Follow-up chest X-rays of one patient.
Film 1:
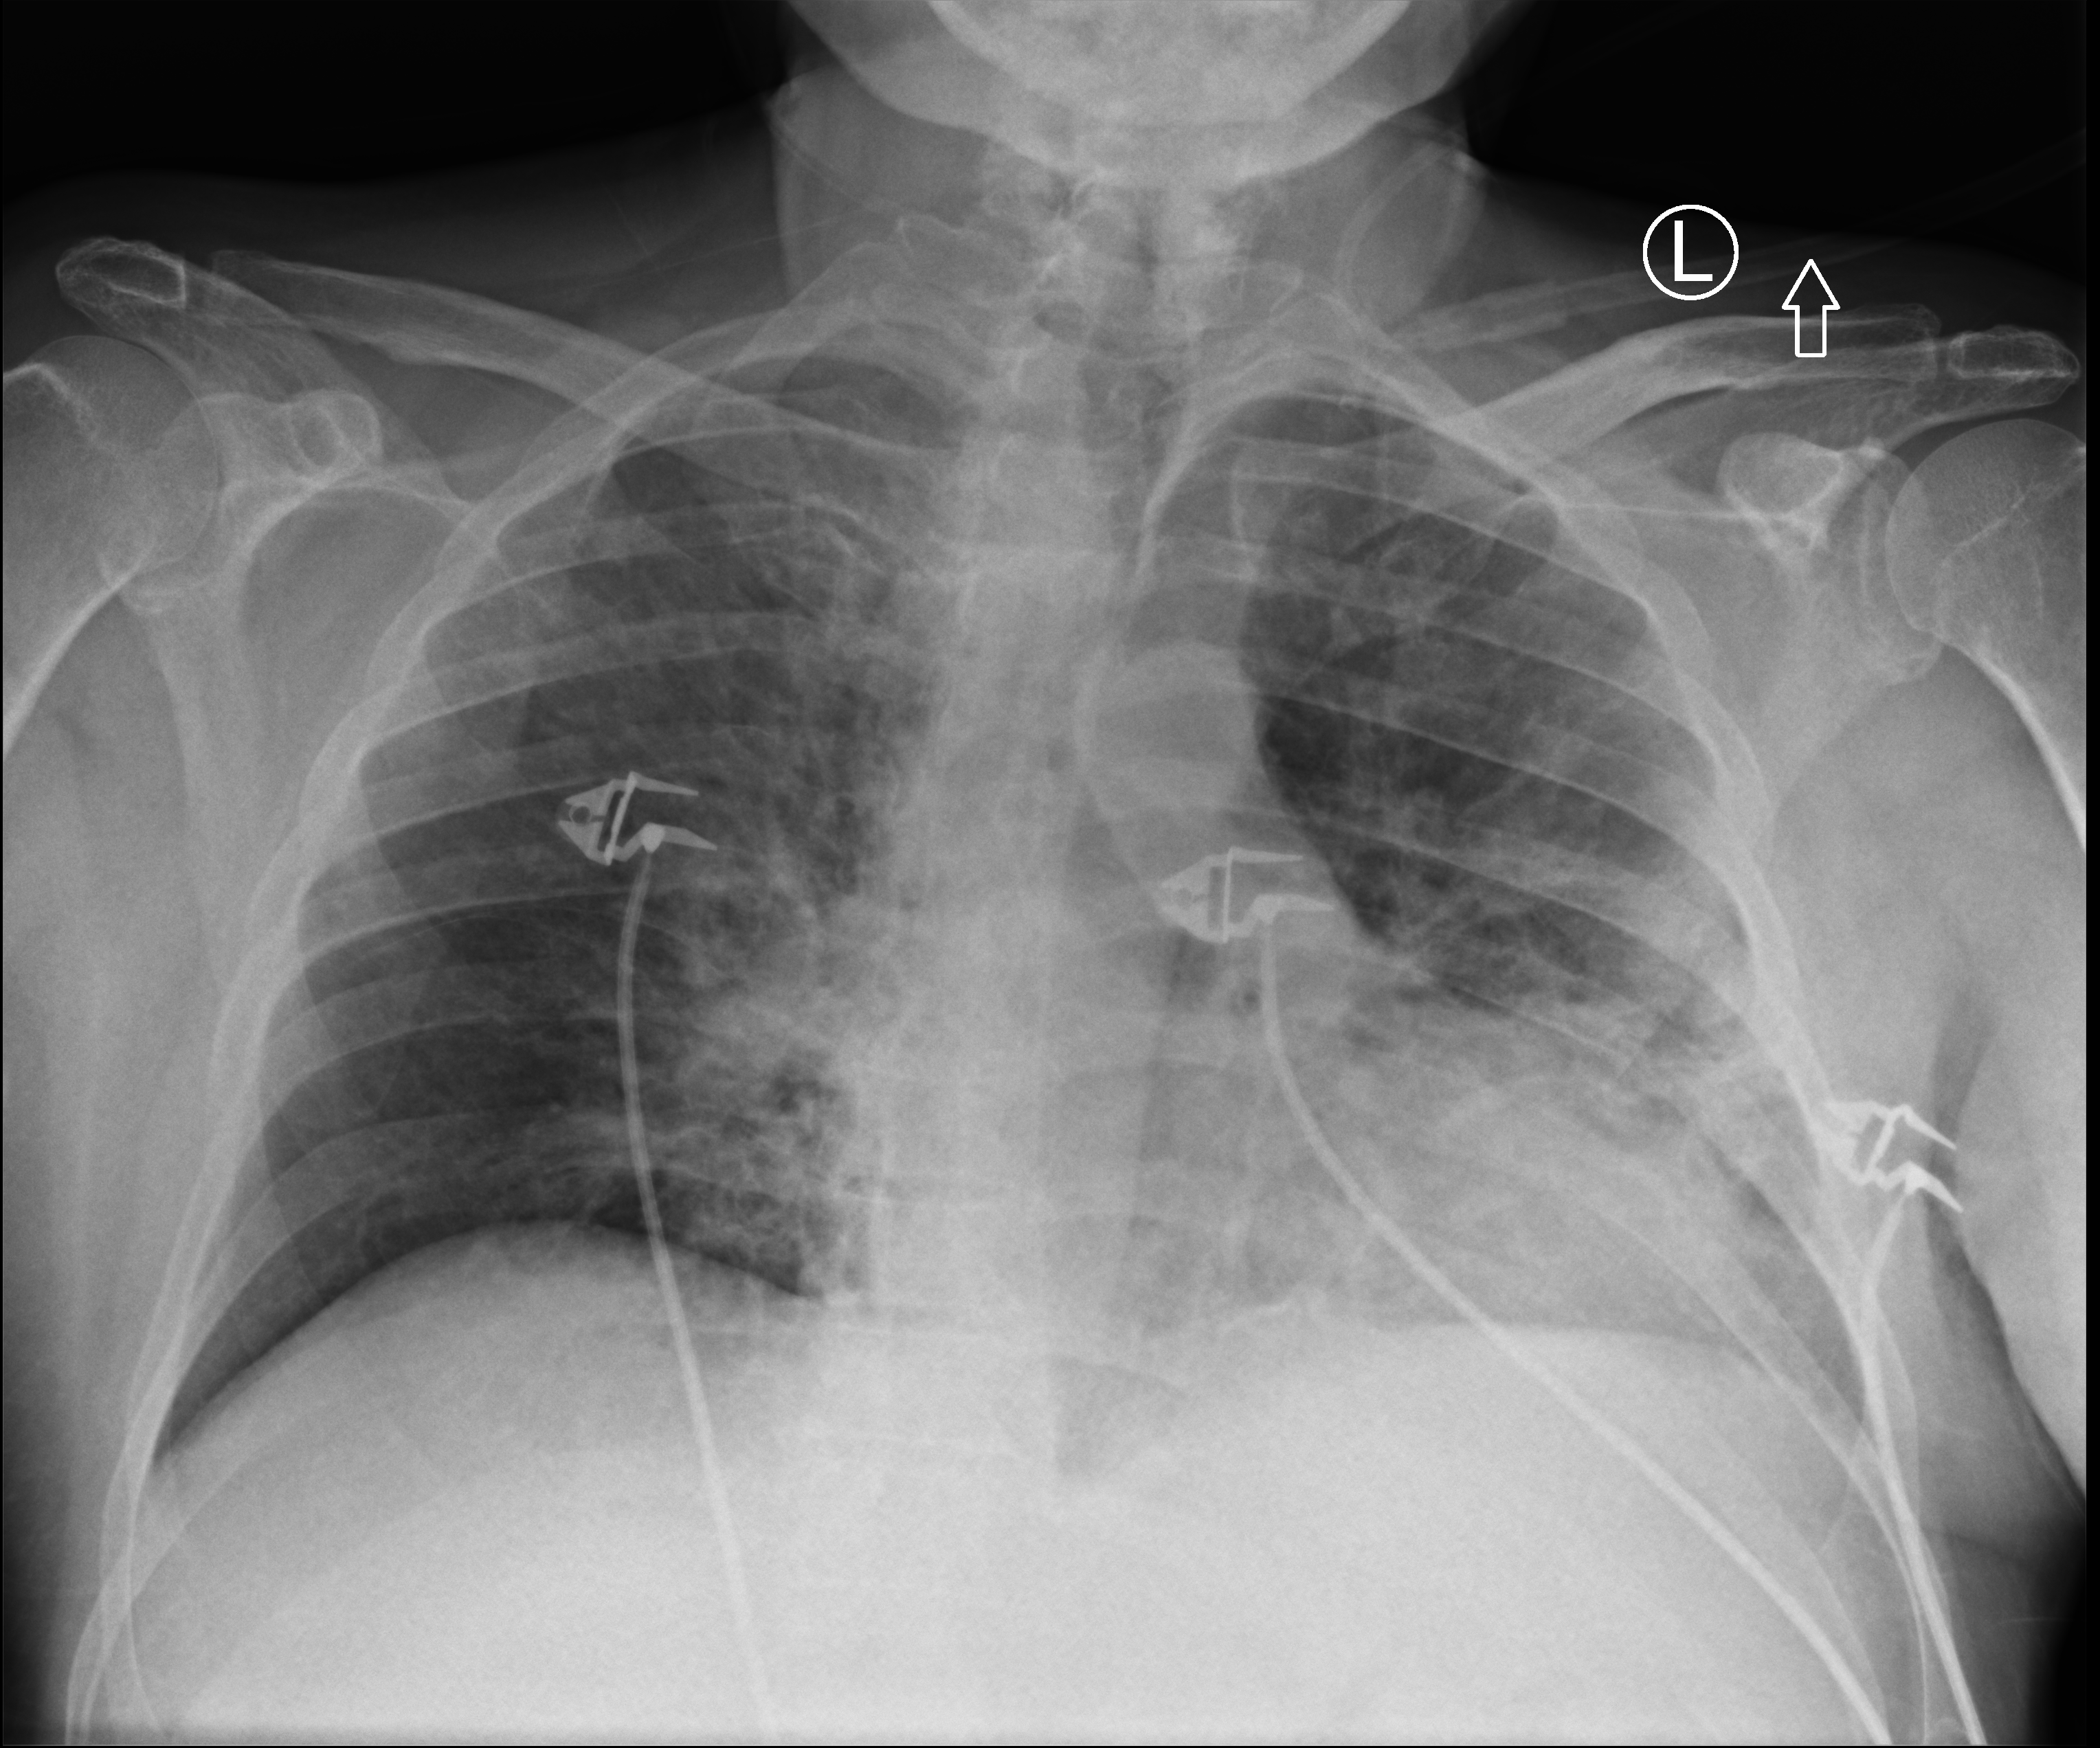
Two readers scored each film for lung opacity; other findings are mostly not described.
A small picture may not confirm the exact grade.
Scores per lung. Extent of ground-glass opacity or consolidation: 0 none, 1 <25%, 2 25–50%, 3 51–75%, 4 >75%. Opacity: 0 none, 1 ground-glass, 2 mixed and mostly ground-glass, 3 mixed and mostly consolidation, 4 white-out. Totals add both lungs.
Reader 1: extent right 3, left 3 (total 6); opacity right 1, left 1 (total 2).
Reader 2: extent right 1, left 3 (total 4); opacity right 2, left 2 (total 4).
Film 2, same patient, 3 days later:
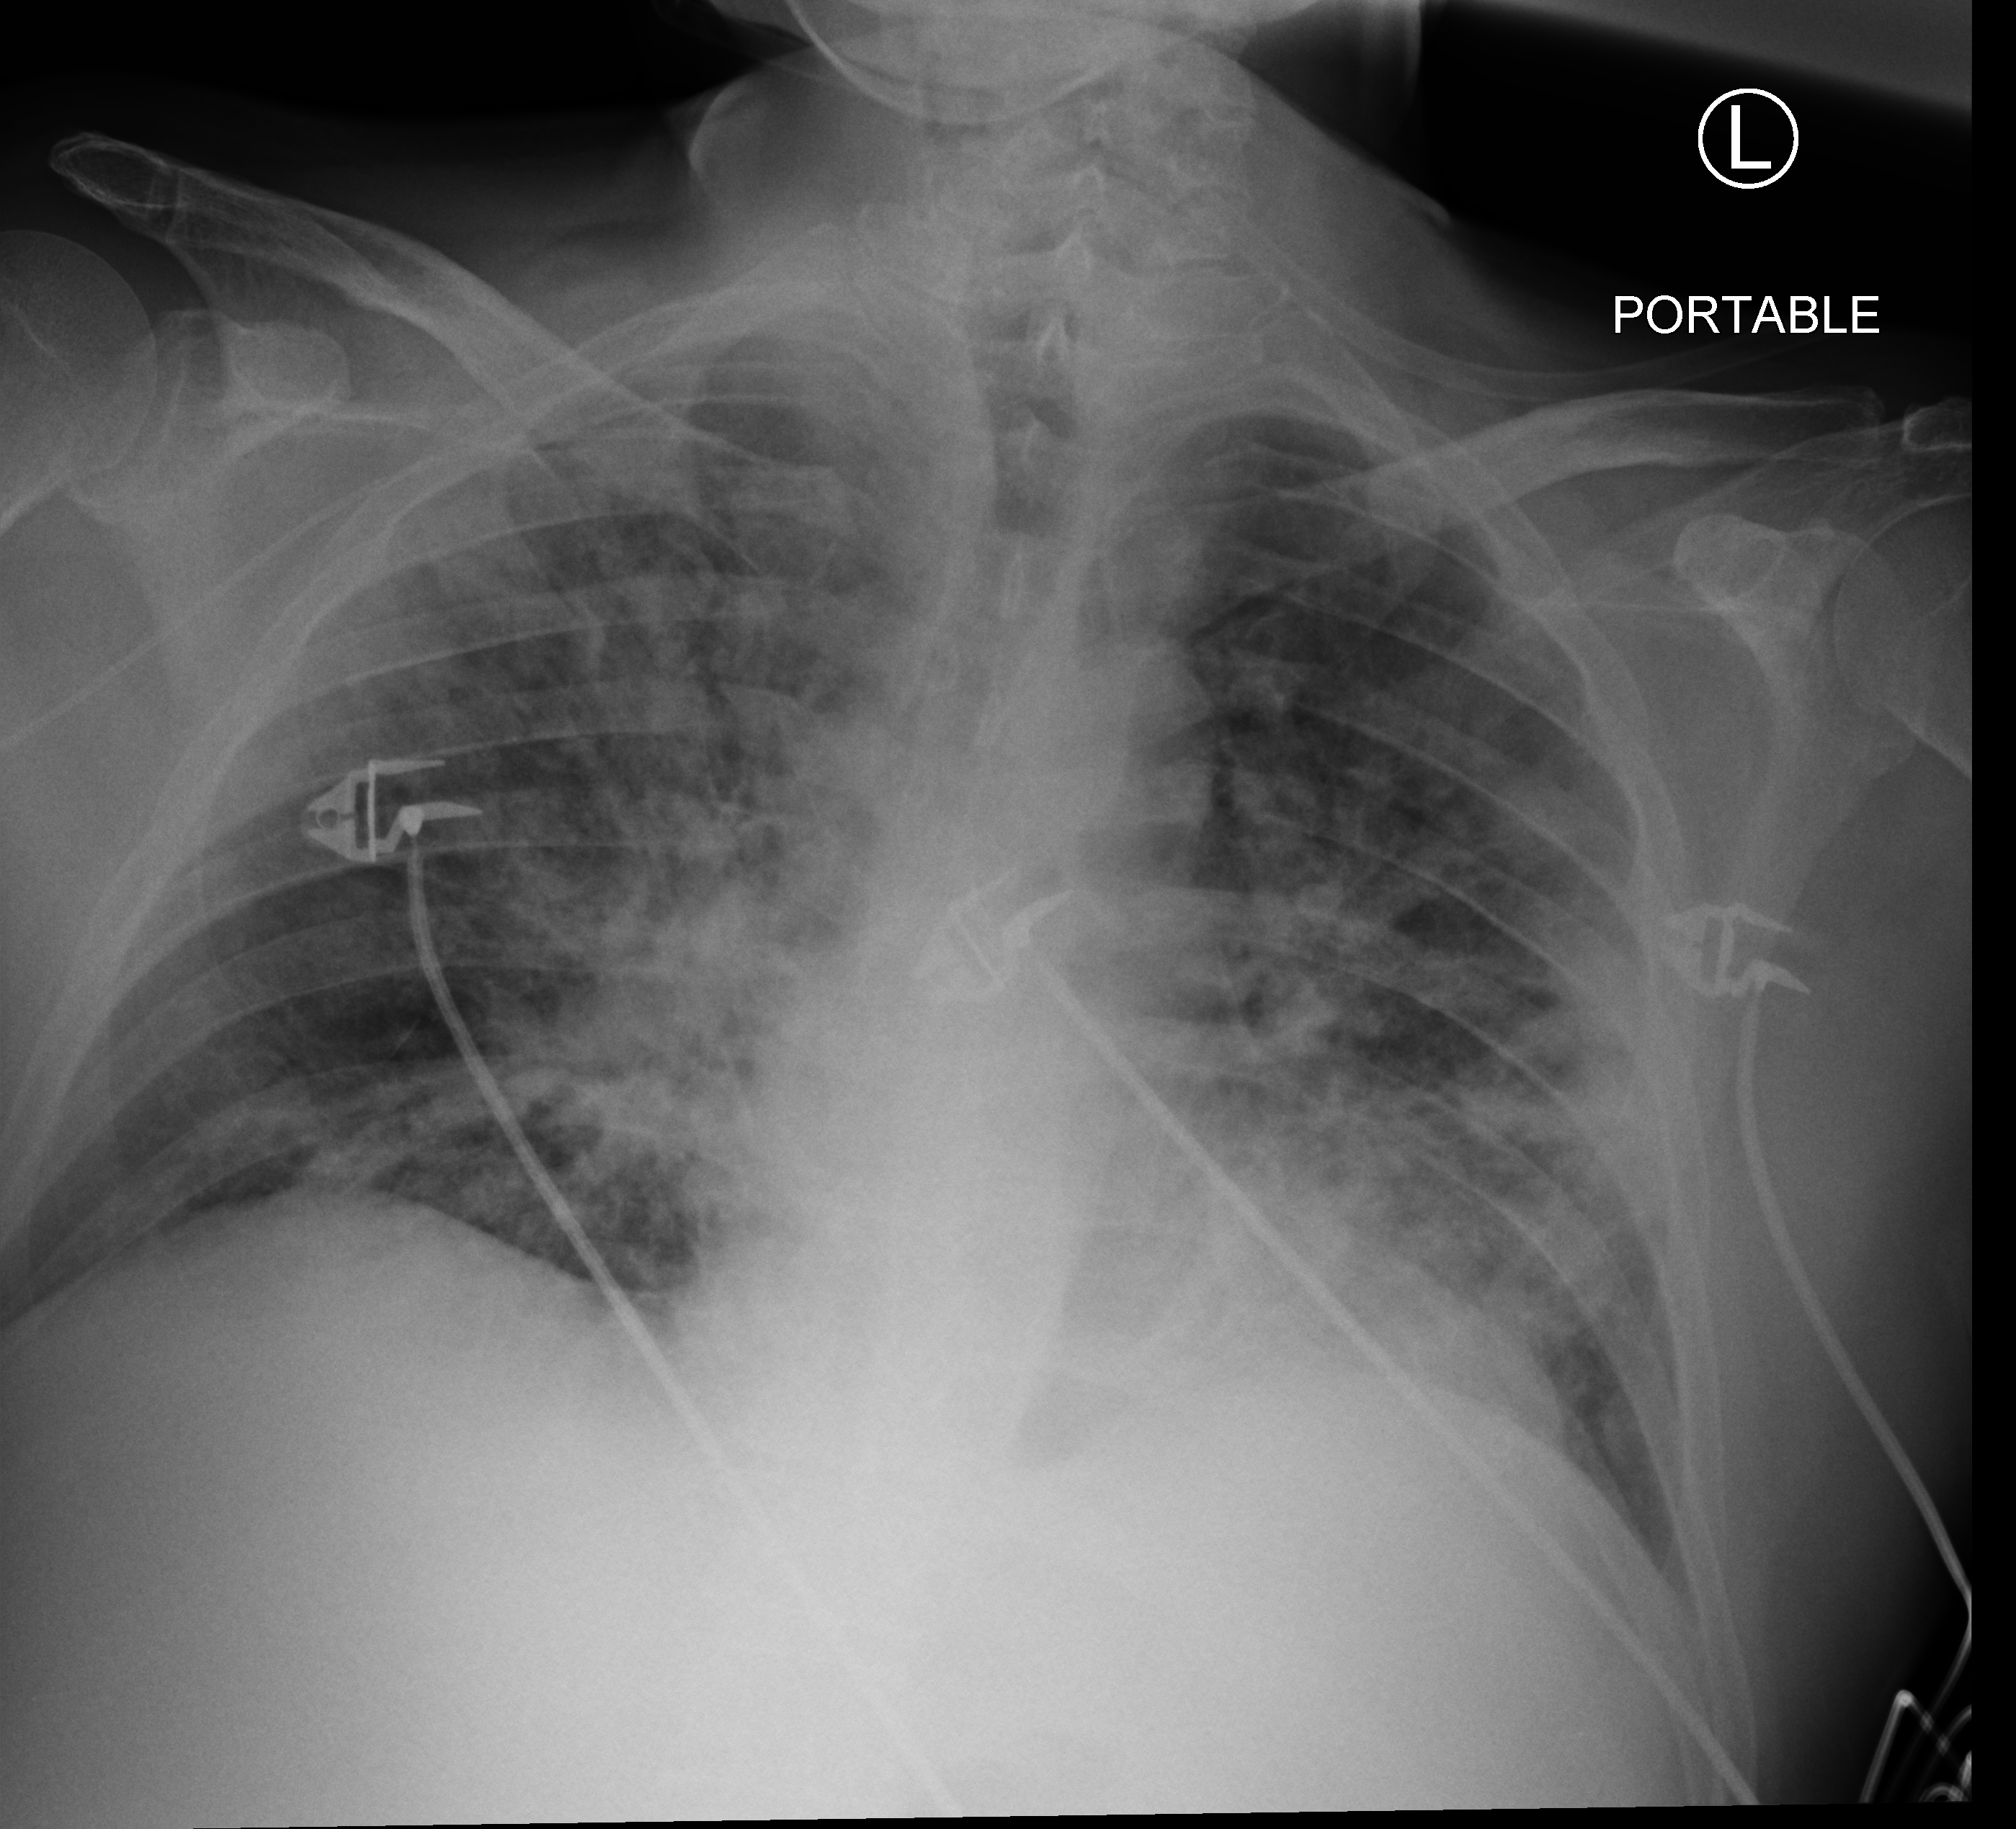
Reader 1: extent right 4, left 3 (total 7); opacity right 2, left 2 (total 4).
Reader 2: extent right 3, left 3 (total 6); opacity right 2, left 2 (total 4).
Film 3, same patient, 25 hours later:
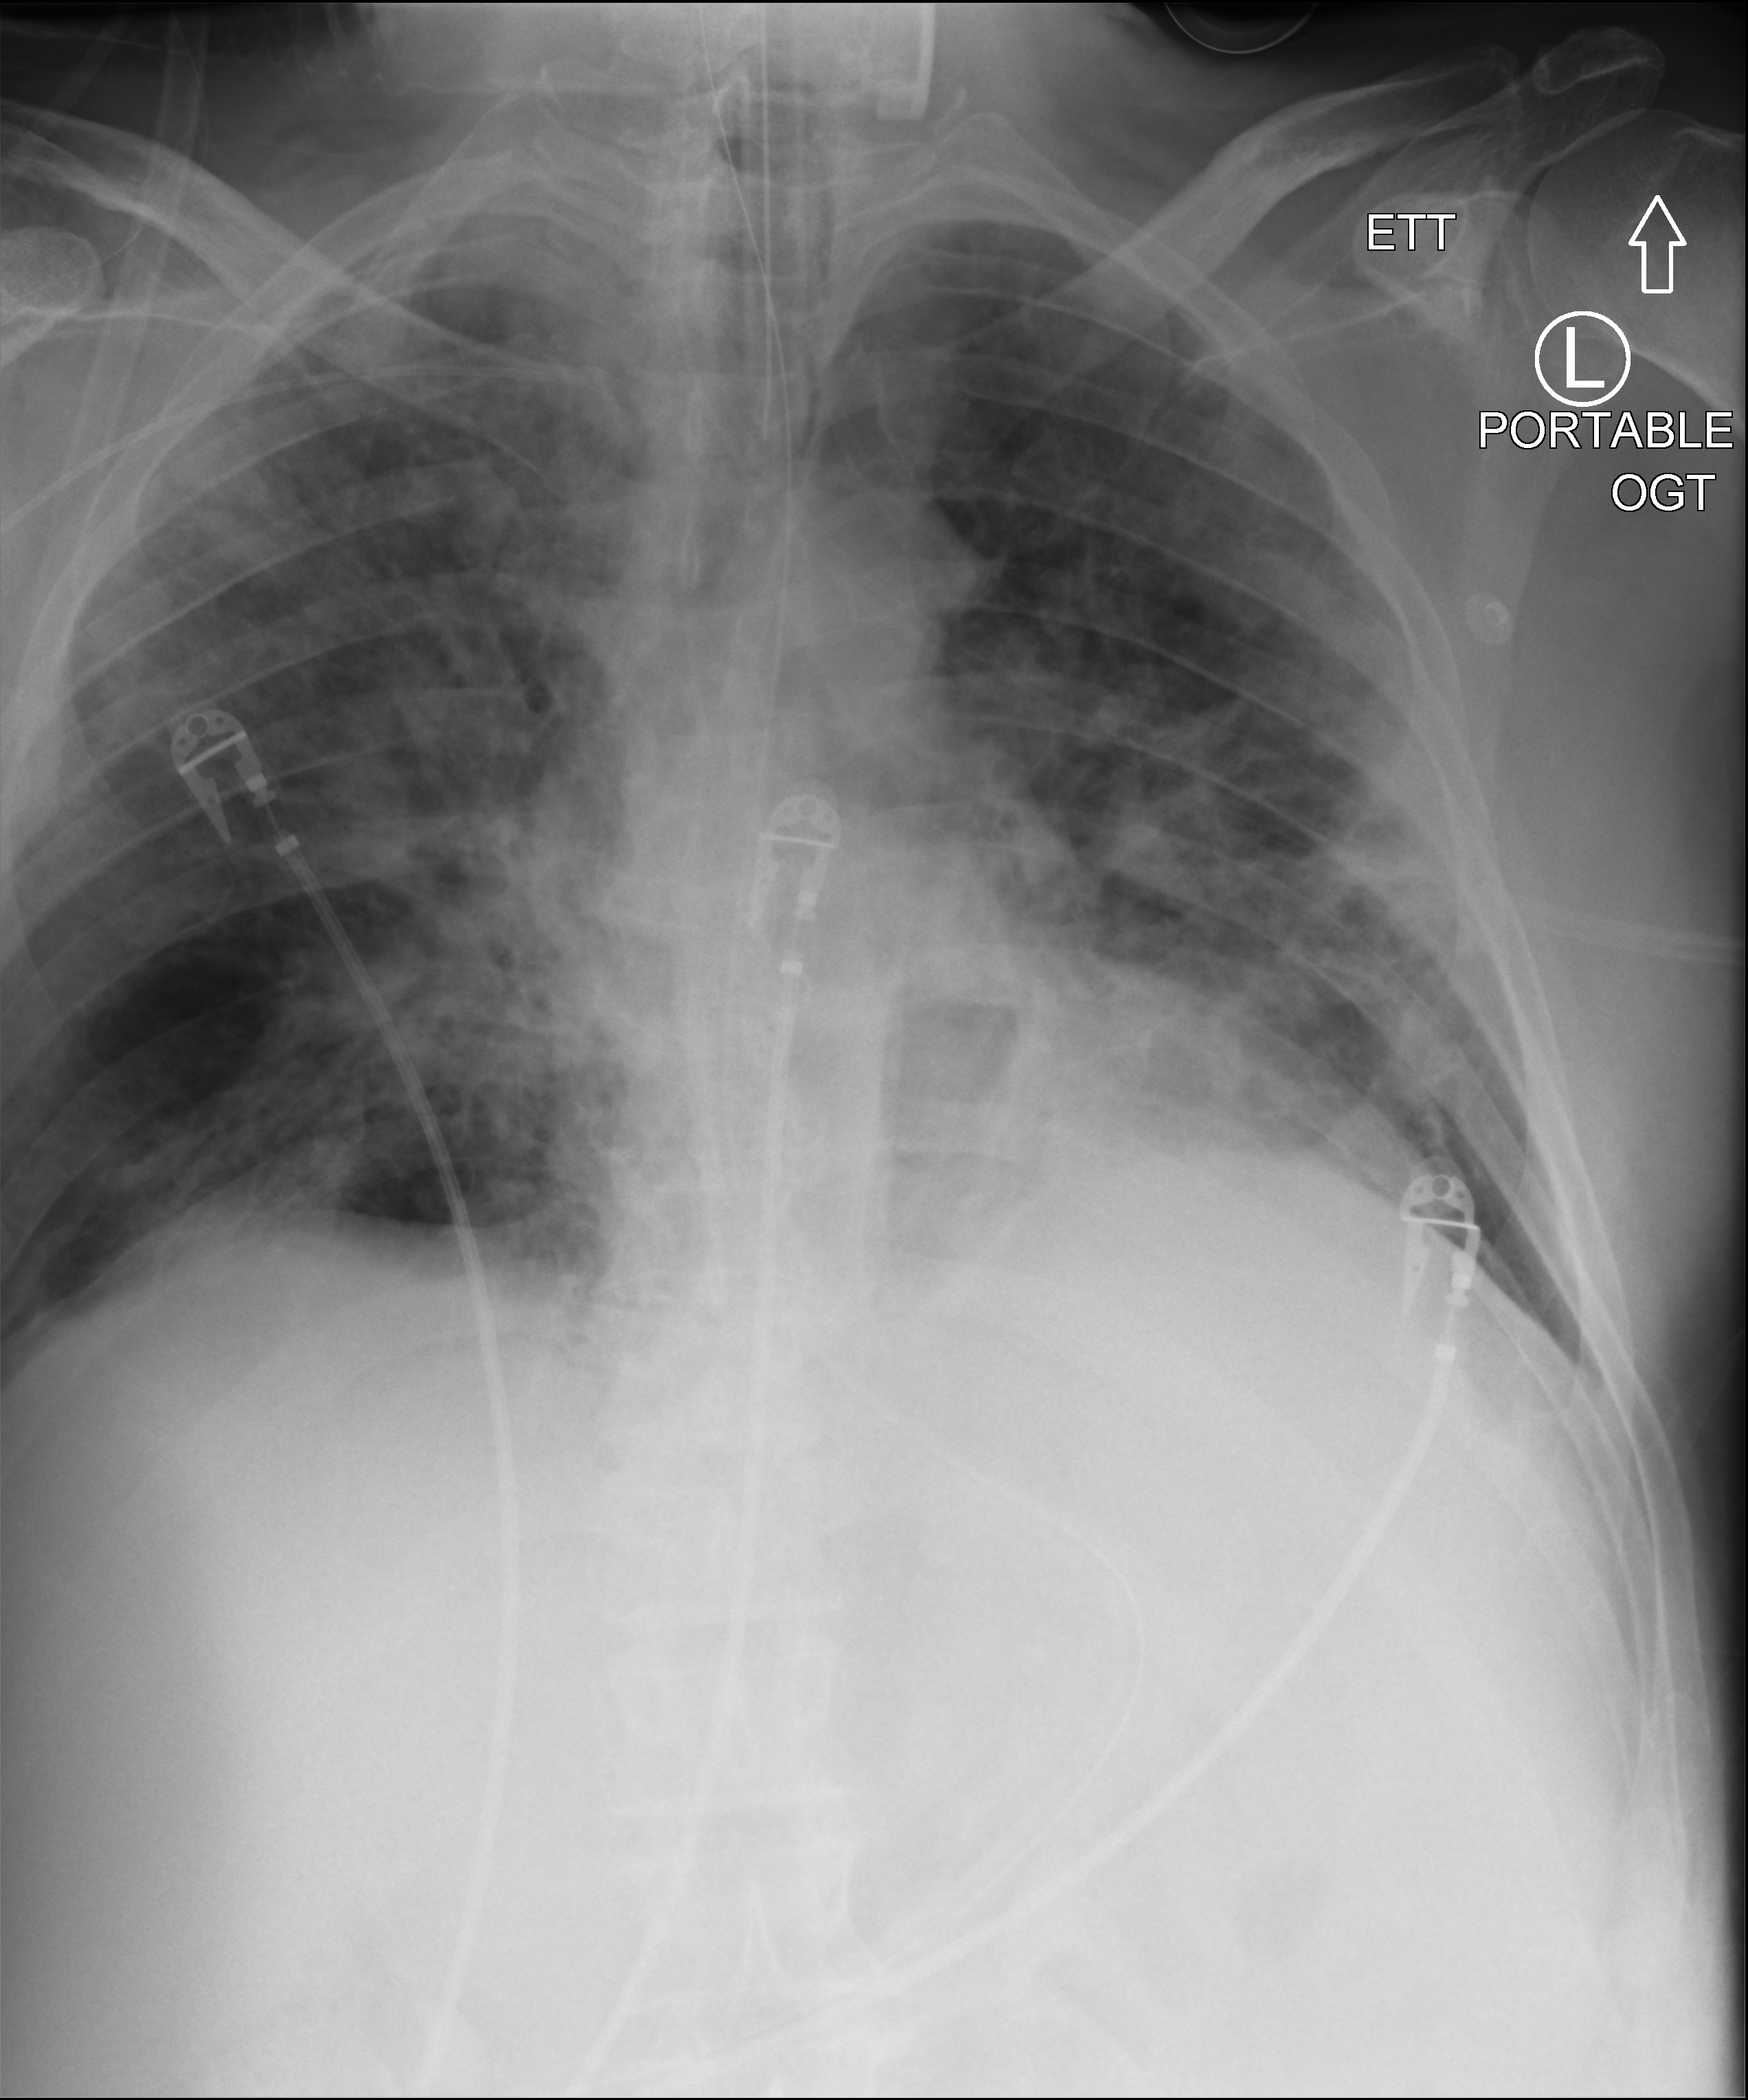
Reader 1: extent right 4, left 3 (total 7); opacity right 2, left 2 (total 4).
Reader 2: extent right 4, left 4 (total 8); opacity right 2, left 2 (total 4).
Mean total extent rose from 5 of 8 on the first film to 7.5 on the last.